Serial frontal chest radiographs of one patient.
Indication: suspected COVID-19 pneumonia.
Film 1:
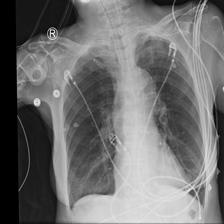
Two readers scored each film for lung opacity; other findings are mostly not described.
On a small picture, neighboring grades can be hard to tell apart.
Right lung: clear to one reader; ground-glass opacity involving under 25% to the other. Left lung: clear to one reader; ground-glass opacity involving under 25% to the other.
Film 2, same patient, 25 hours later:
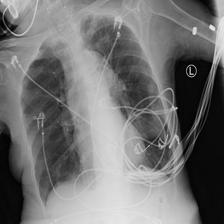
Right lung: clear to one reader; ground-glass opacity involving under 25% to the other. Left lung: clear to one reader; ground-glass opacity involving under 25% to the other.
Mean total extent is 1 of 8 on both the first and the last film.